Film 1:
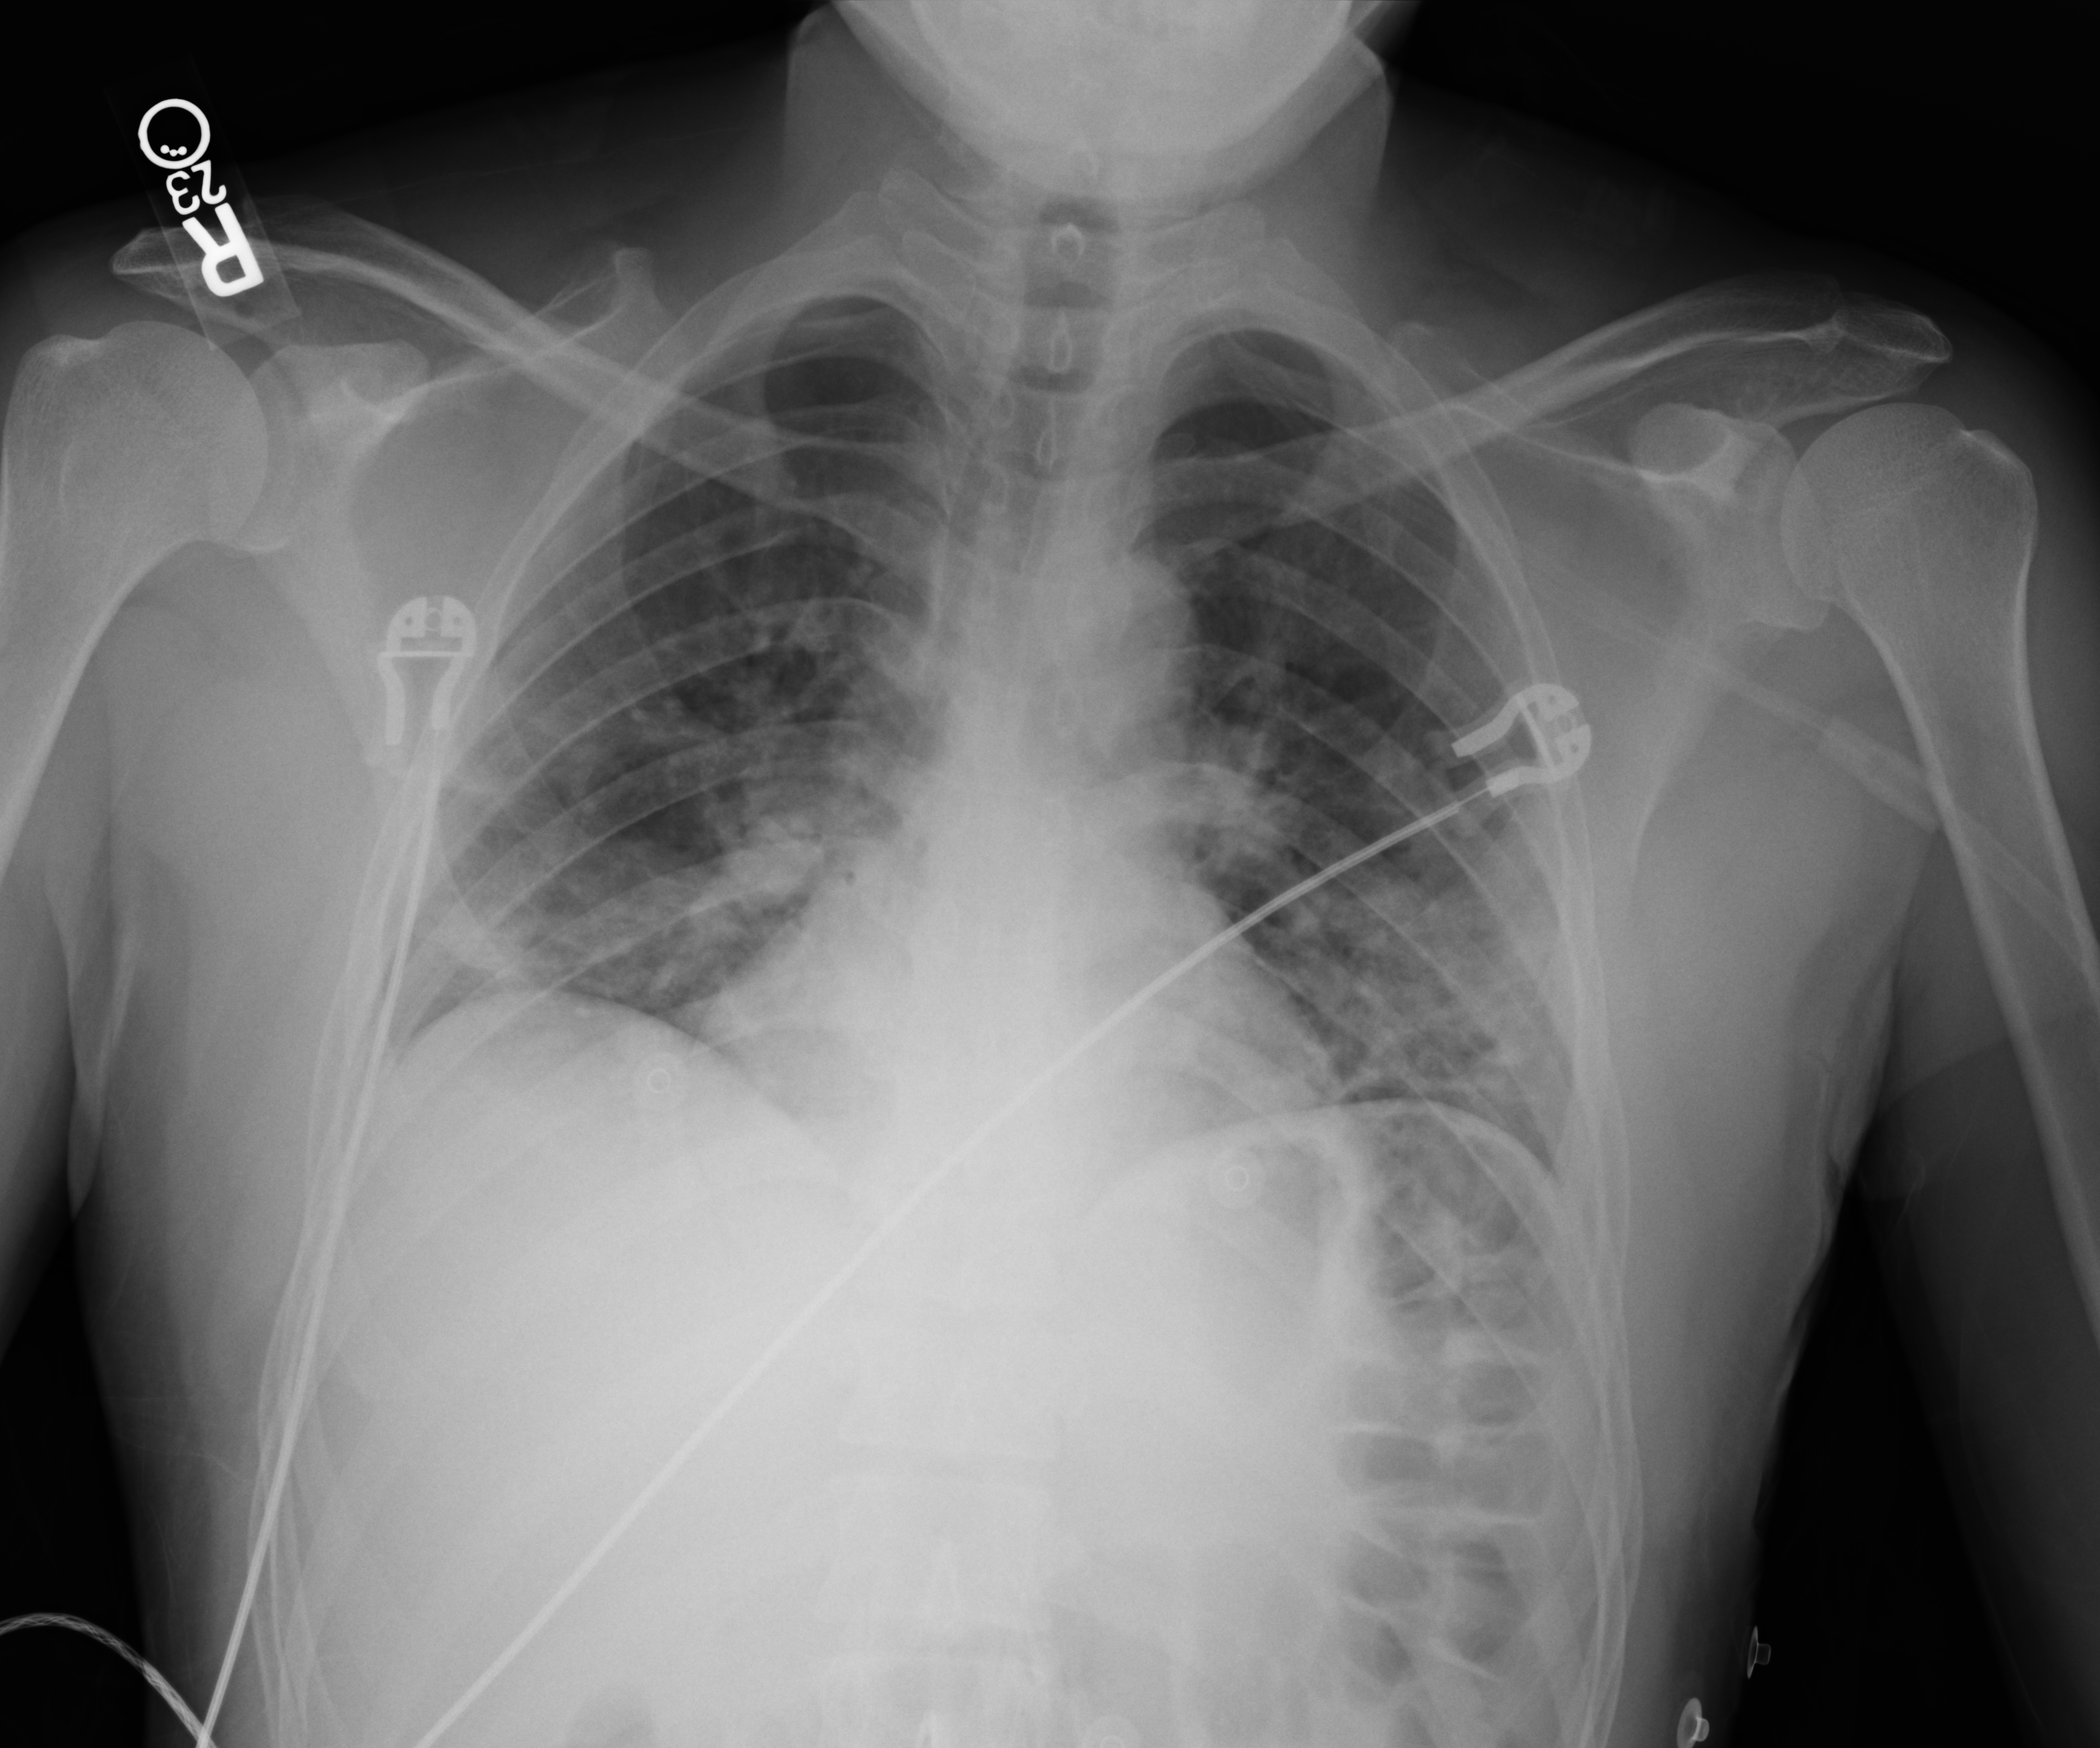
Frontal chest film.
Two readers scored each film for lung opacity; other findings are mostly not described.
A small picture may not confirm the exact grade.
Right lung: one reader saw mixed opacity, mostly consolidation, involving 25–50%; the other saw mixed opacity, mostly ground-glass, involving 25–50%. Left lung: one reader saw mixed opacity, mostly consolidation, involving 25–50%; the other saw mixed opacity, mostly ground-glass, involving 25–50%.
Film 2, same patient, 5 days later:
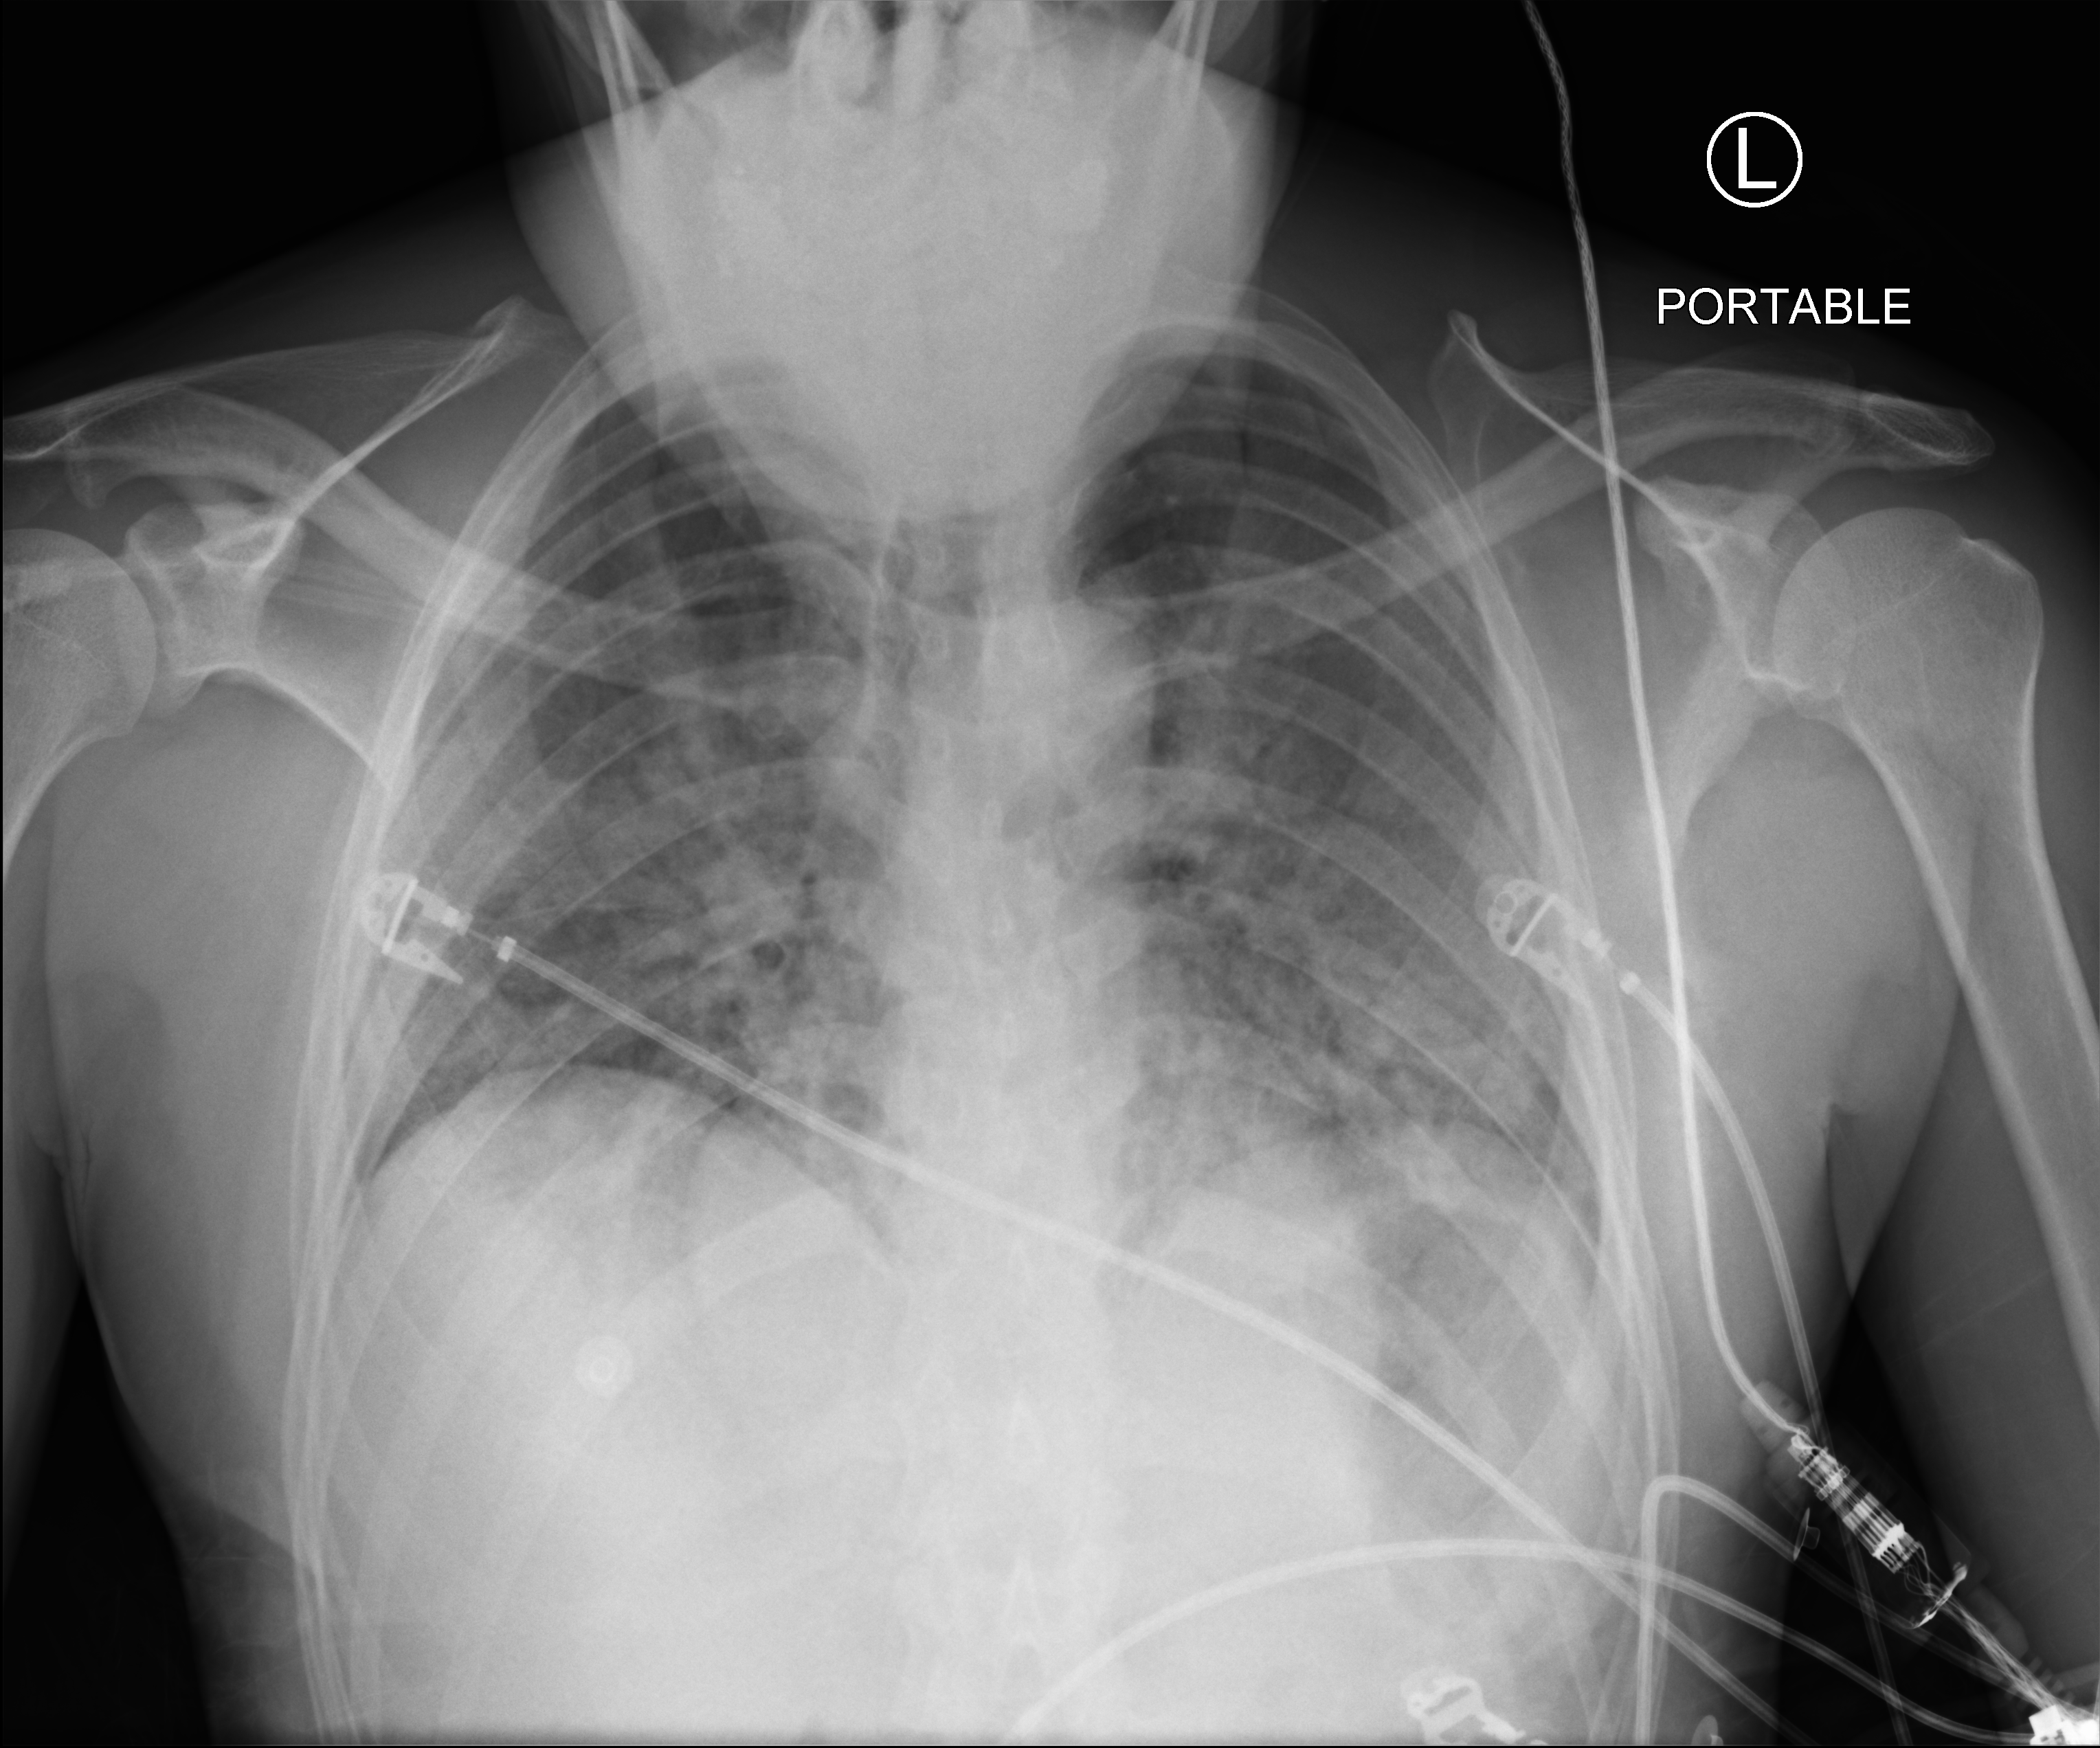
Right lung: one reader saw mixed opacity, mostly consolidation, involving 51–75%; the other saw mixed opacity, mostly ground-glass, involving 25–50%. Left lung: one reader saw mixed opacity, mostly consolidation, involving 51–75%; the other saw mixed opacity, mostly ground-glass, involving 25–50%.
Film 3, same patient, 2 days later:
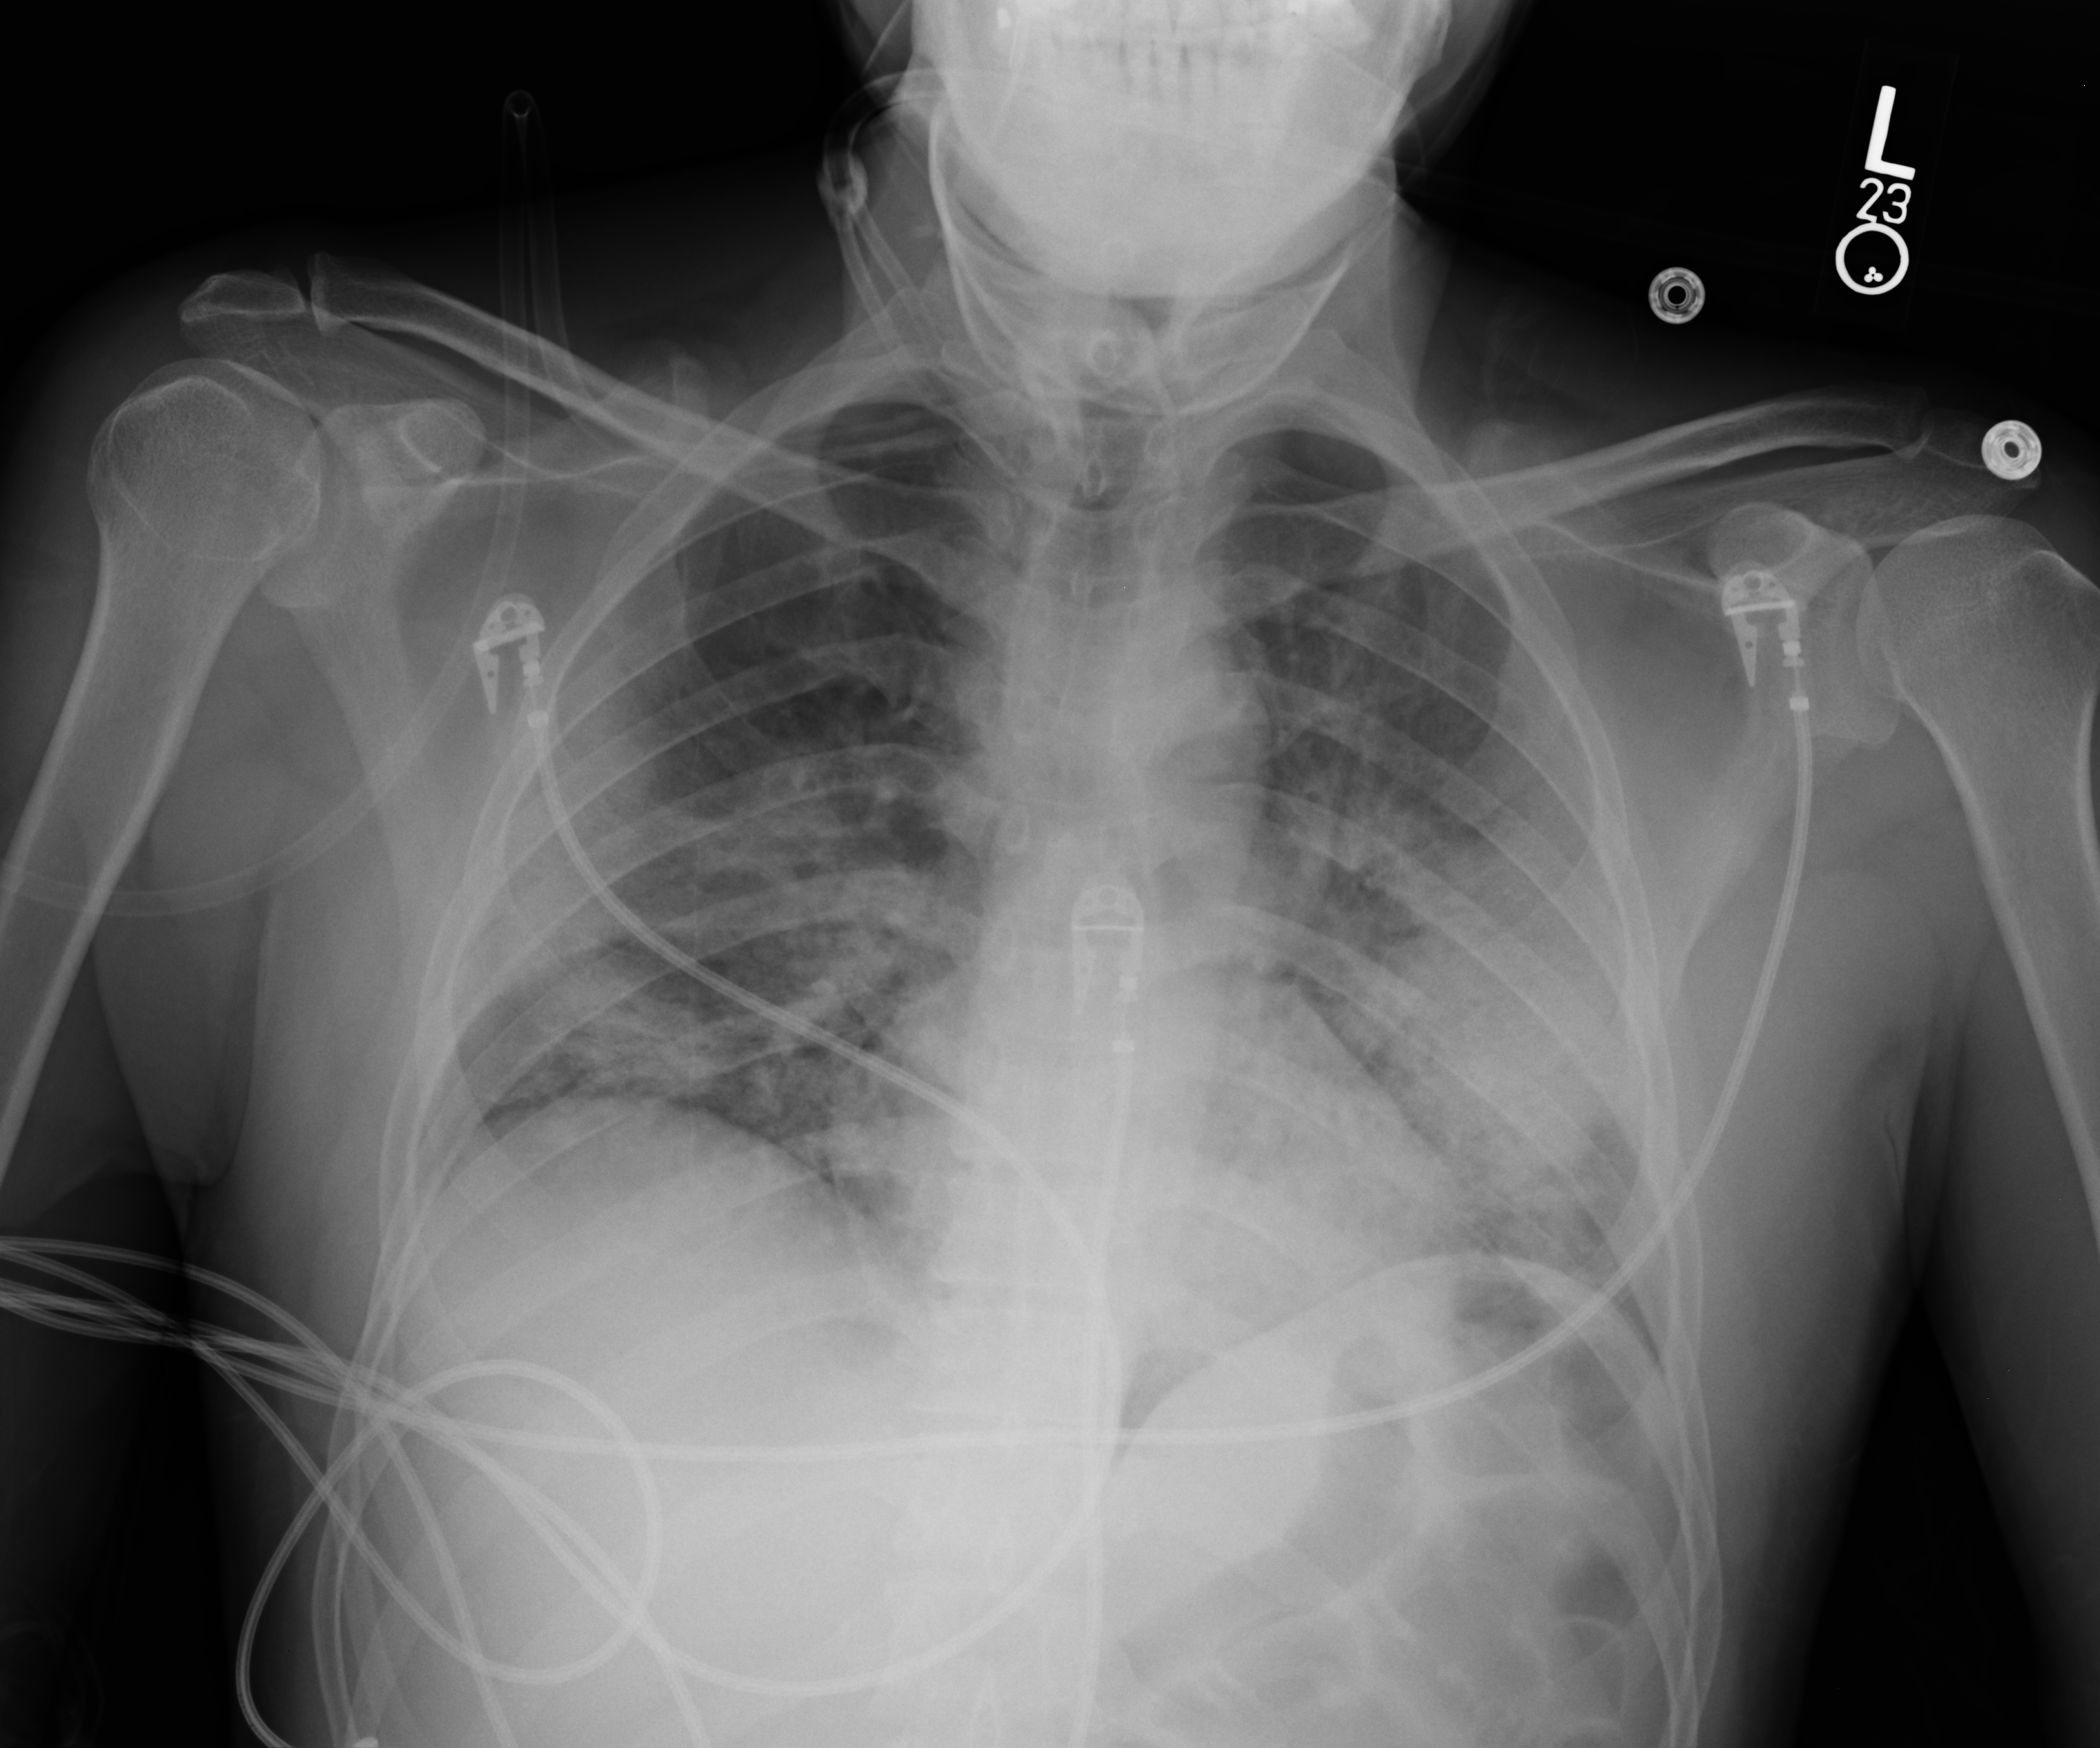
Right lung: one reader saw mixed opacity, mostly consolidation, involving 51–75%; the other saw mixed opacity, mostly ground-glass, involving 25–50%. Left lung: mixed opacity, mostly consolidation, involving 25–75% (readers differ).
From the first film to the last, mean total extent rose from 4 to 5 of 8.